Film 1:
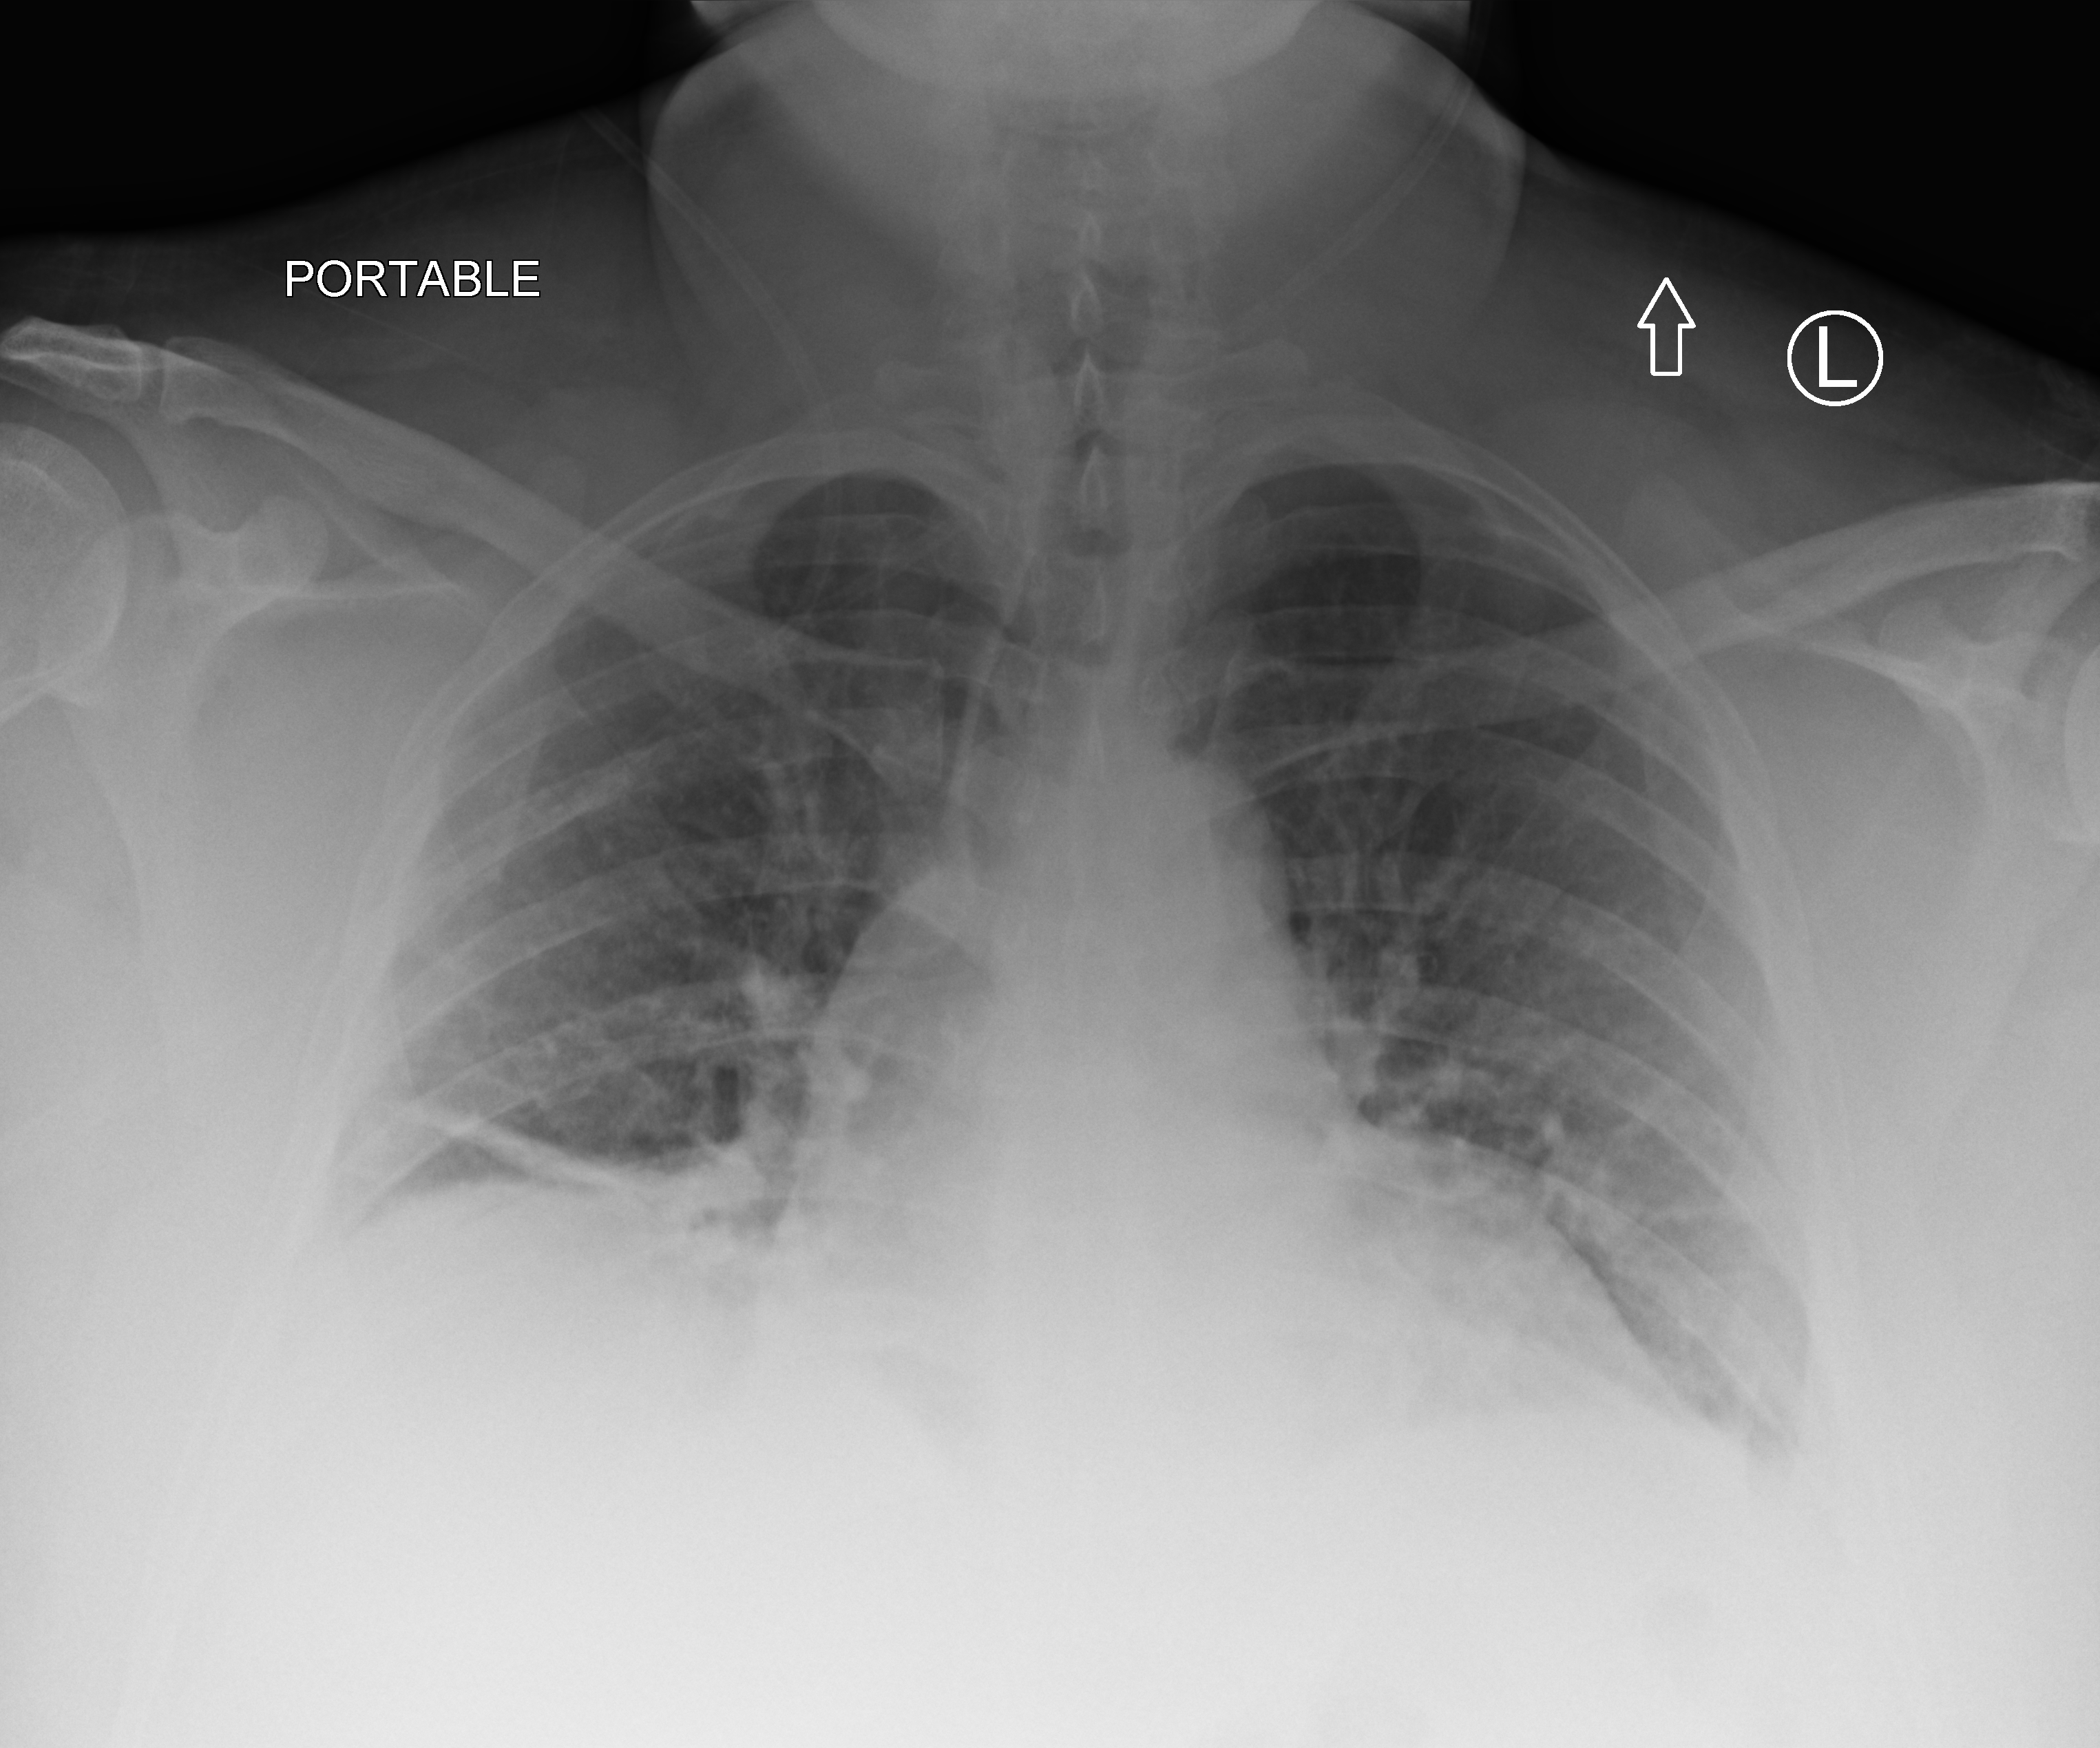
Frontal chest radiograph.
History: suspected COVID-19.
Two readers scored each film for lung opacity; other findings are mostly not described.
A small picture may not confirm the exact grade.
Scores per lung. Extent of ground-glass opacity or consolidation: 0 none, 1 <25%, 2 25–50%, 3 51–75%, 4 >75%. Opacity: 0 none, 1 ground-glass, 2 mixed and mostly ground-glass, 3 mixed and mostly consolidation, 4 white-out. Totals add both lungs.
Reader 1: extent right 1, left 0 (total 1); opacity right 2, left 0 (total 2).
Reader 2: extent right 1, left 1 (total 2); opacity right 2, left 1 (total 3).
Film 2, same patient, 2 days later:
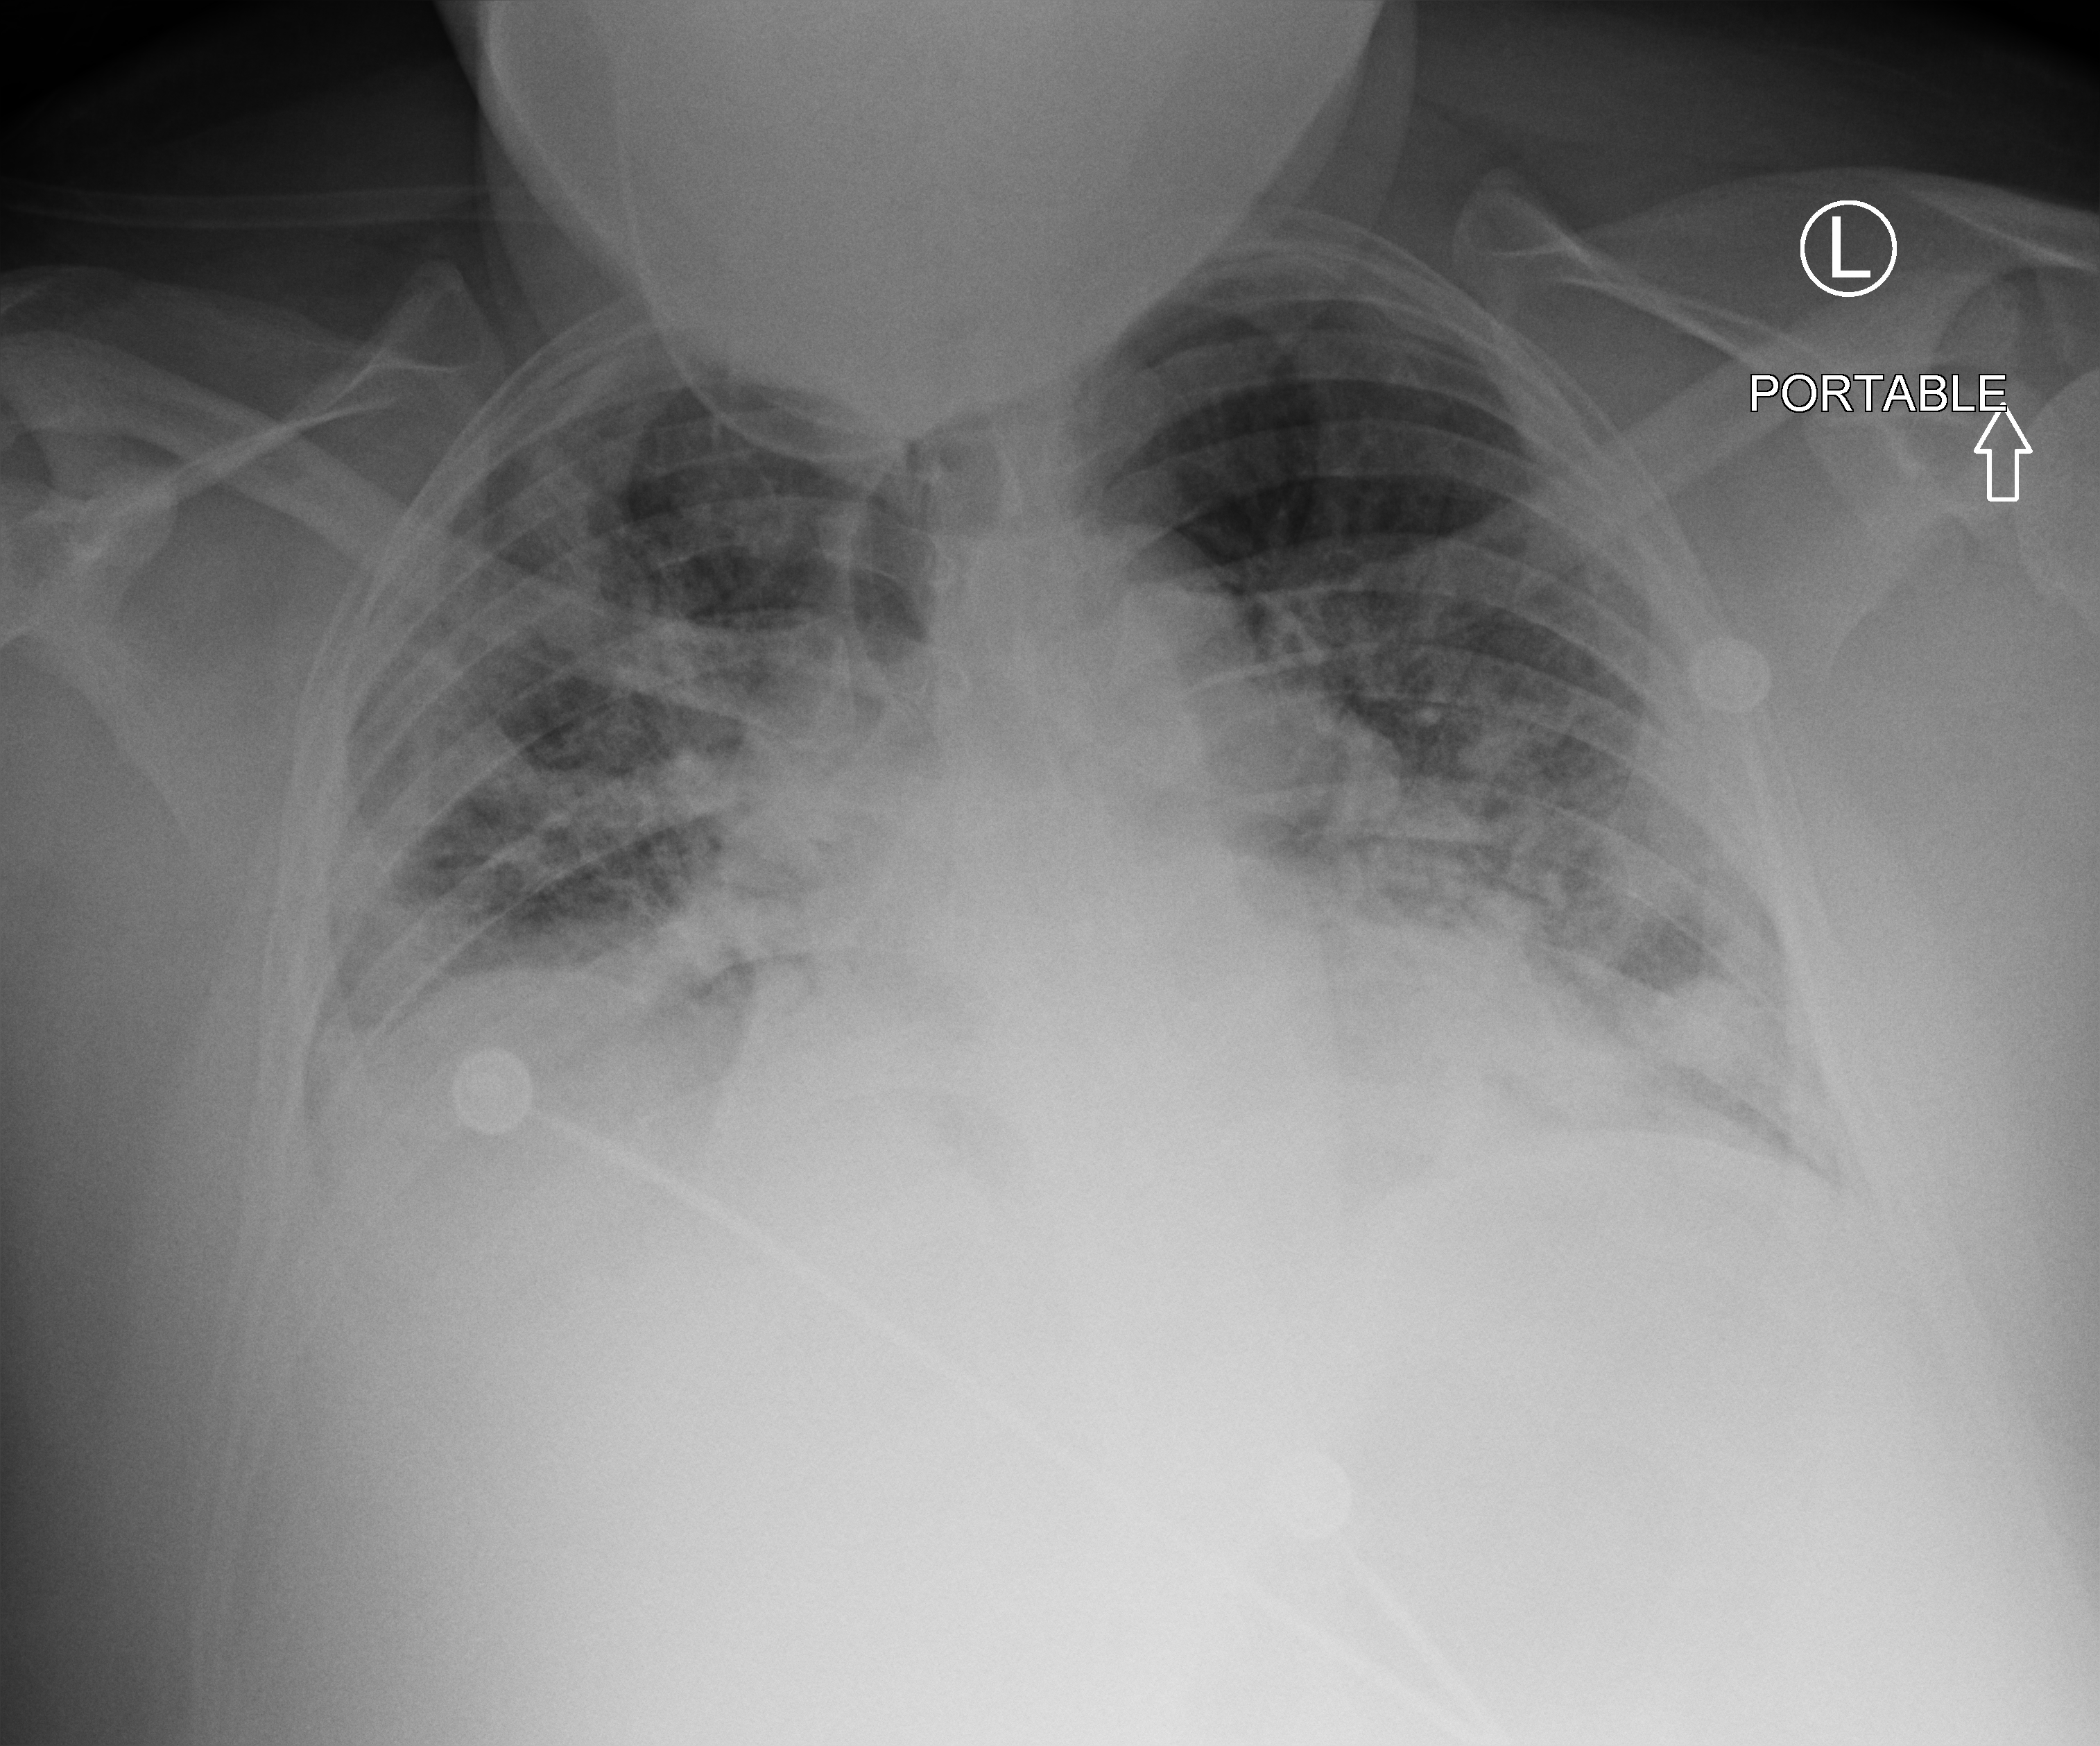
Reader 1: extent right 2, left 2 (total 4); opacity right 2, left 2 (total 4).
Reader 2: extent right 4, left 2 (total 6); opacity right 1, left 2 (total 3).
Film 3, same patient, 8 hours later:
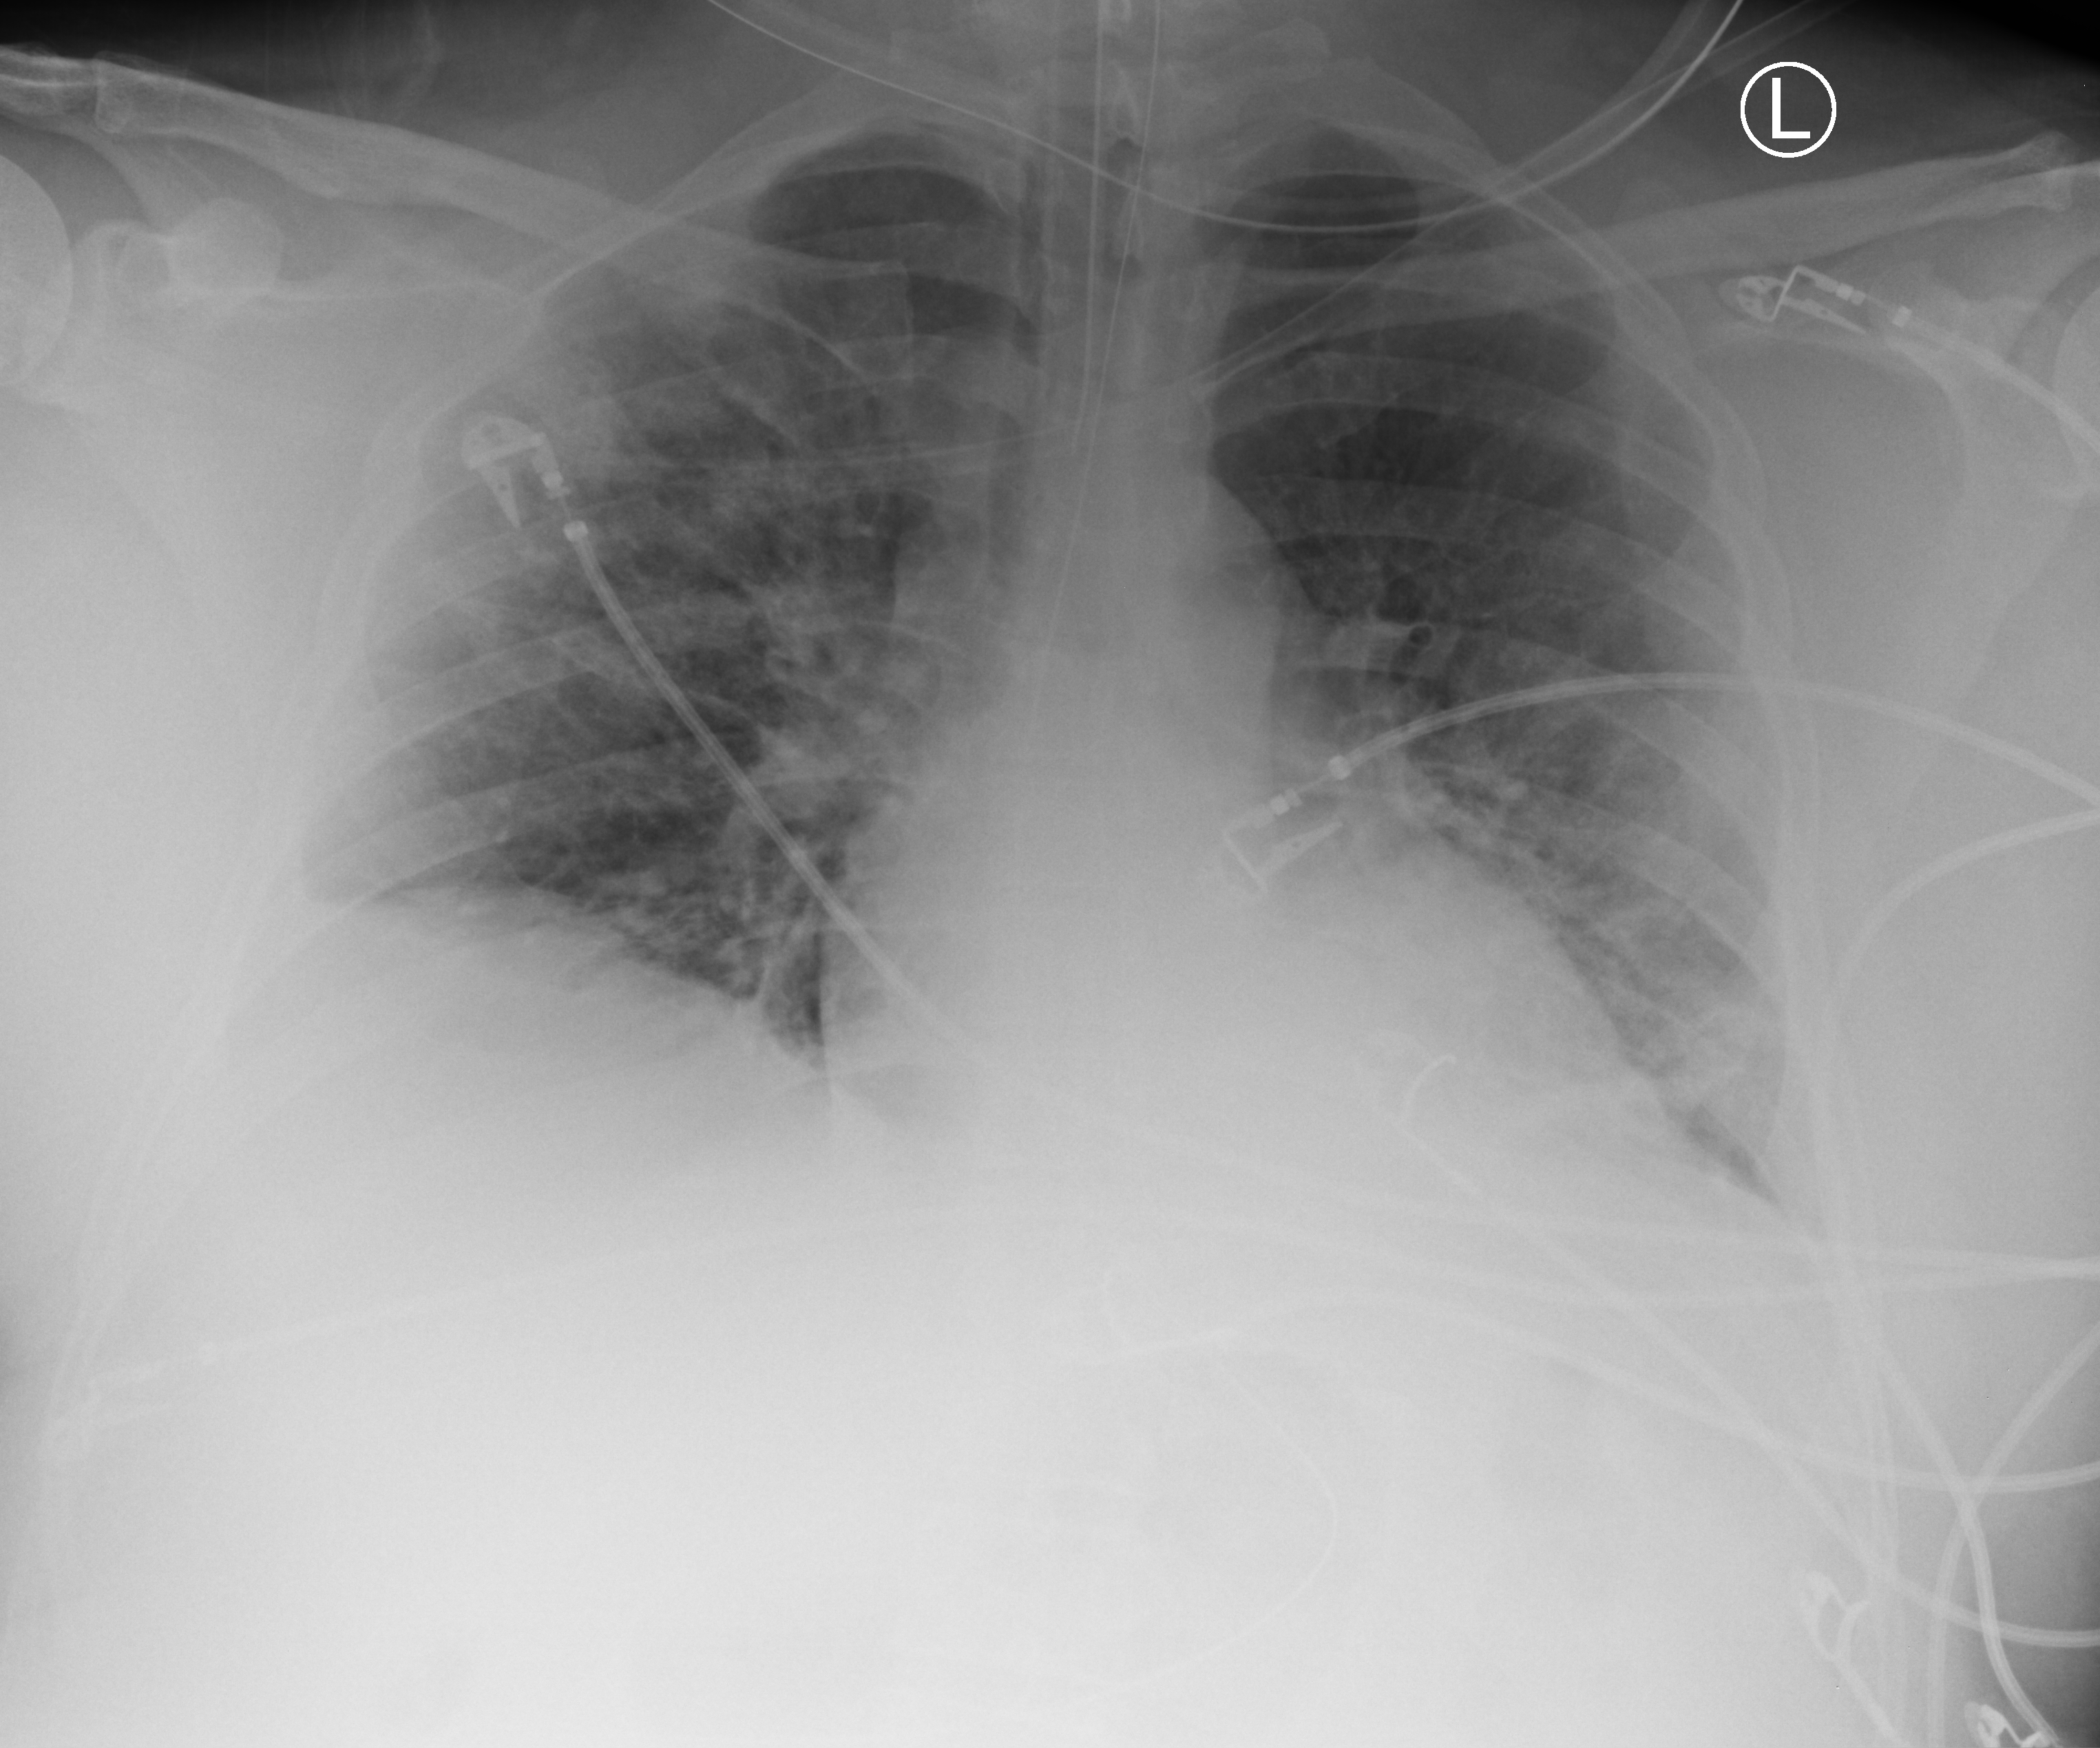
Reader 1: extent right 2, left 1 (total 3); opacity right 1, left 2 (total 3).
Reader 2: extent right 3, left 2 (total 5); opacity right 1, left 2 (total 3).
Mean total extent rose from 1.5 of 8 on the first film to 4 on the last.